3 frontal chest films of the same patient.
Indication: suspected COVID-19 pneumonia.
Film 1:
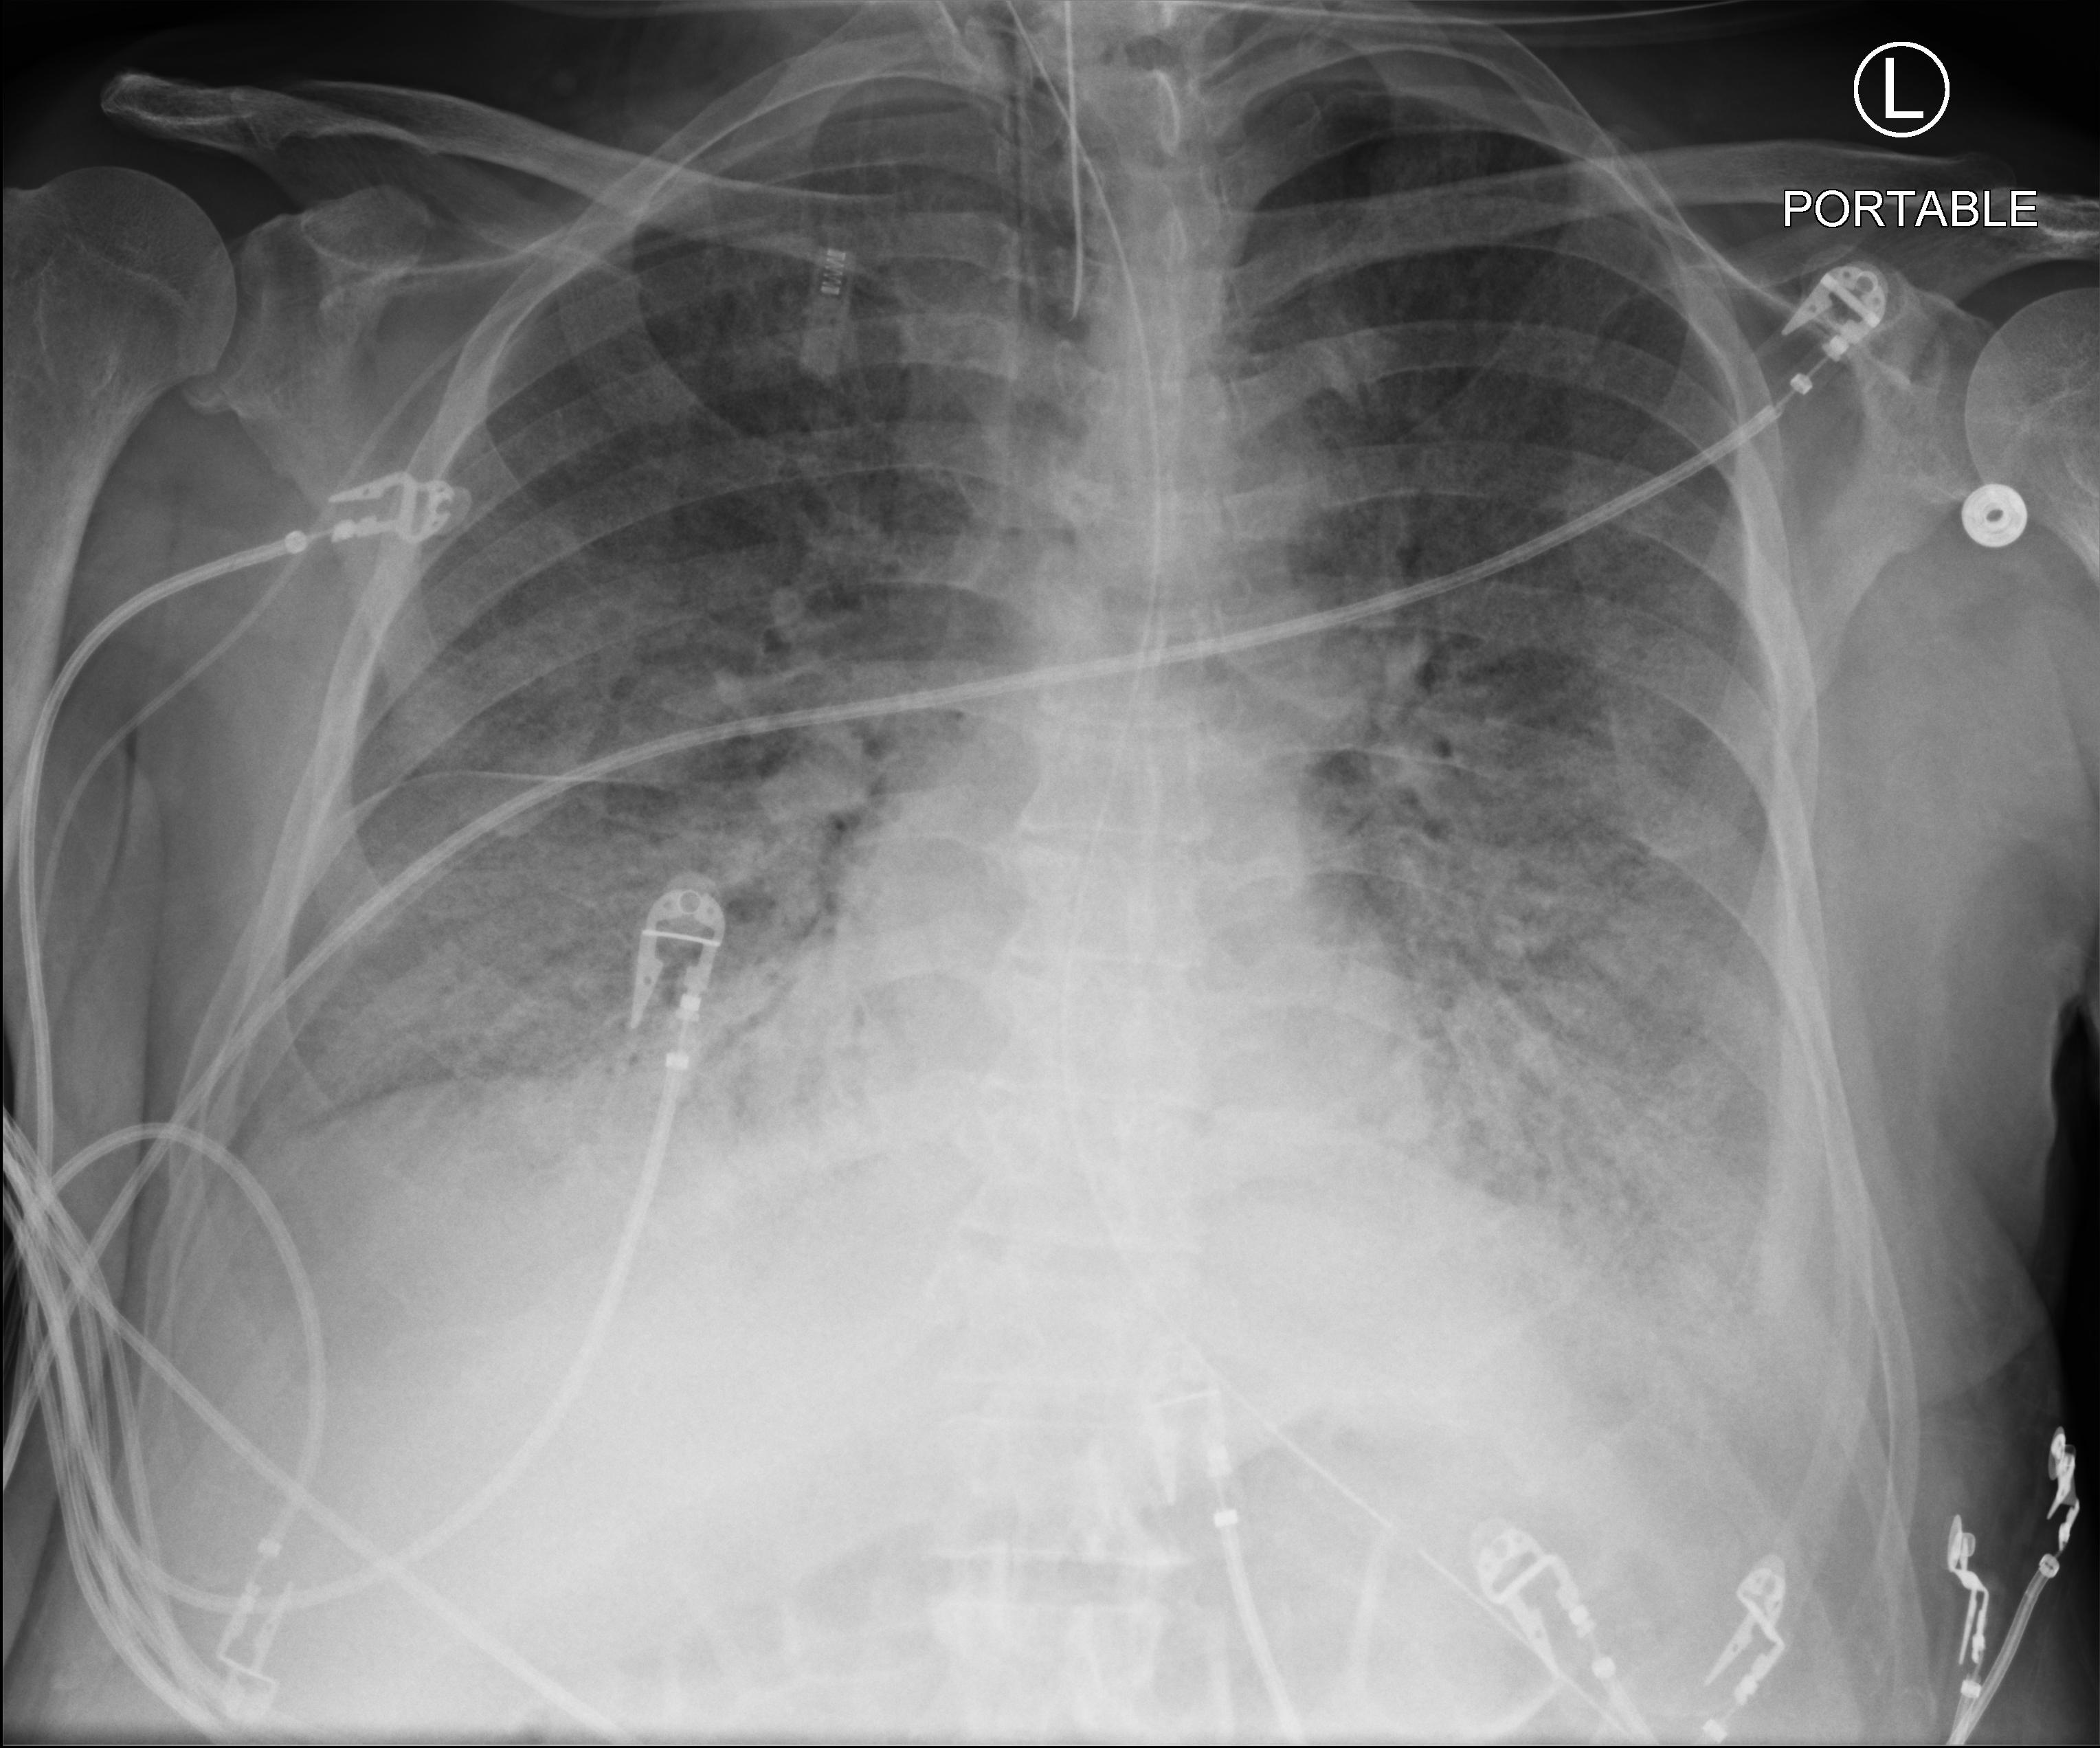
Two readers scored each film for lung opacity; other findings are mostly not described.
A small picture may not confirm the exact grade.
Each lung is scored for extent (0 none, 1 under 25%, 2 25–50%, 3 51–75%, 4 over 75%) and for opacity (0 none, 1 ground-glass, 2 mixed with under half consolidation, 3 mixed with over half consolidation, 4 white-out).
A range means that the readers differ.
Right lung extent 3, opacity 2–3; left lung extent 3, opacity 2–3. Mean totals: extent 6 of 8, opacity 5 of 8.
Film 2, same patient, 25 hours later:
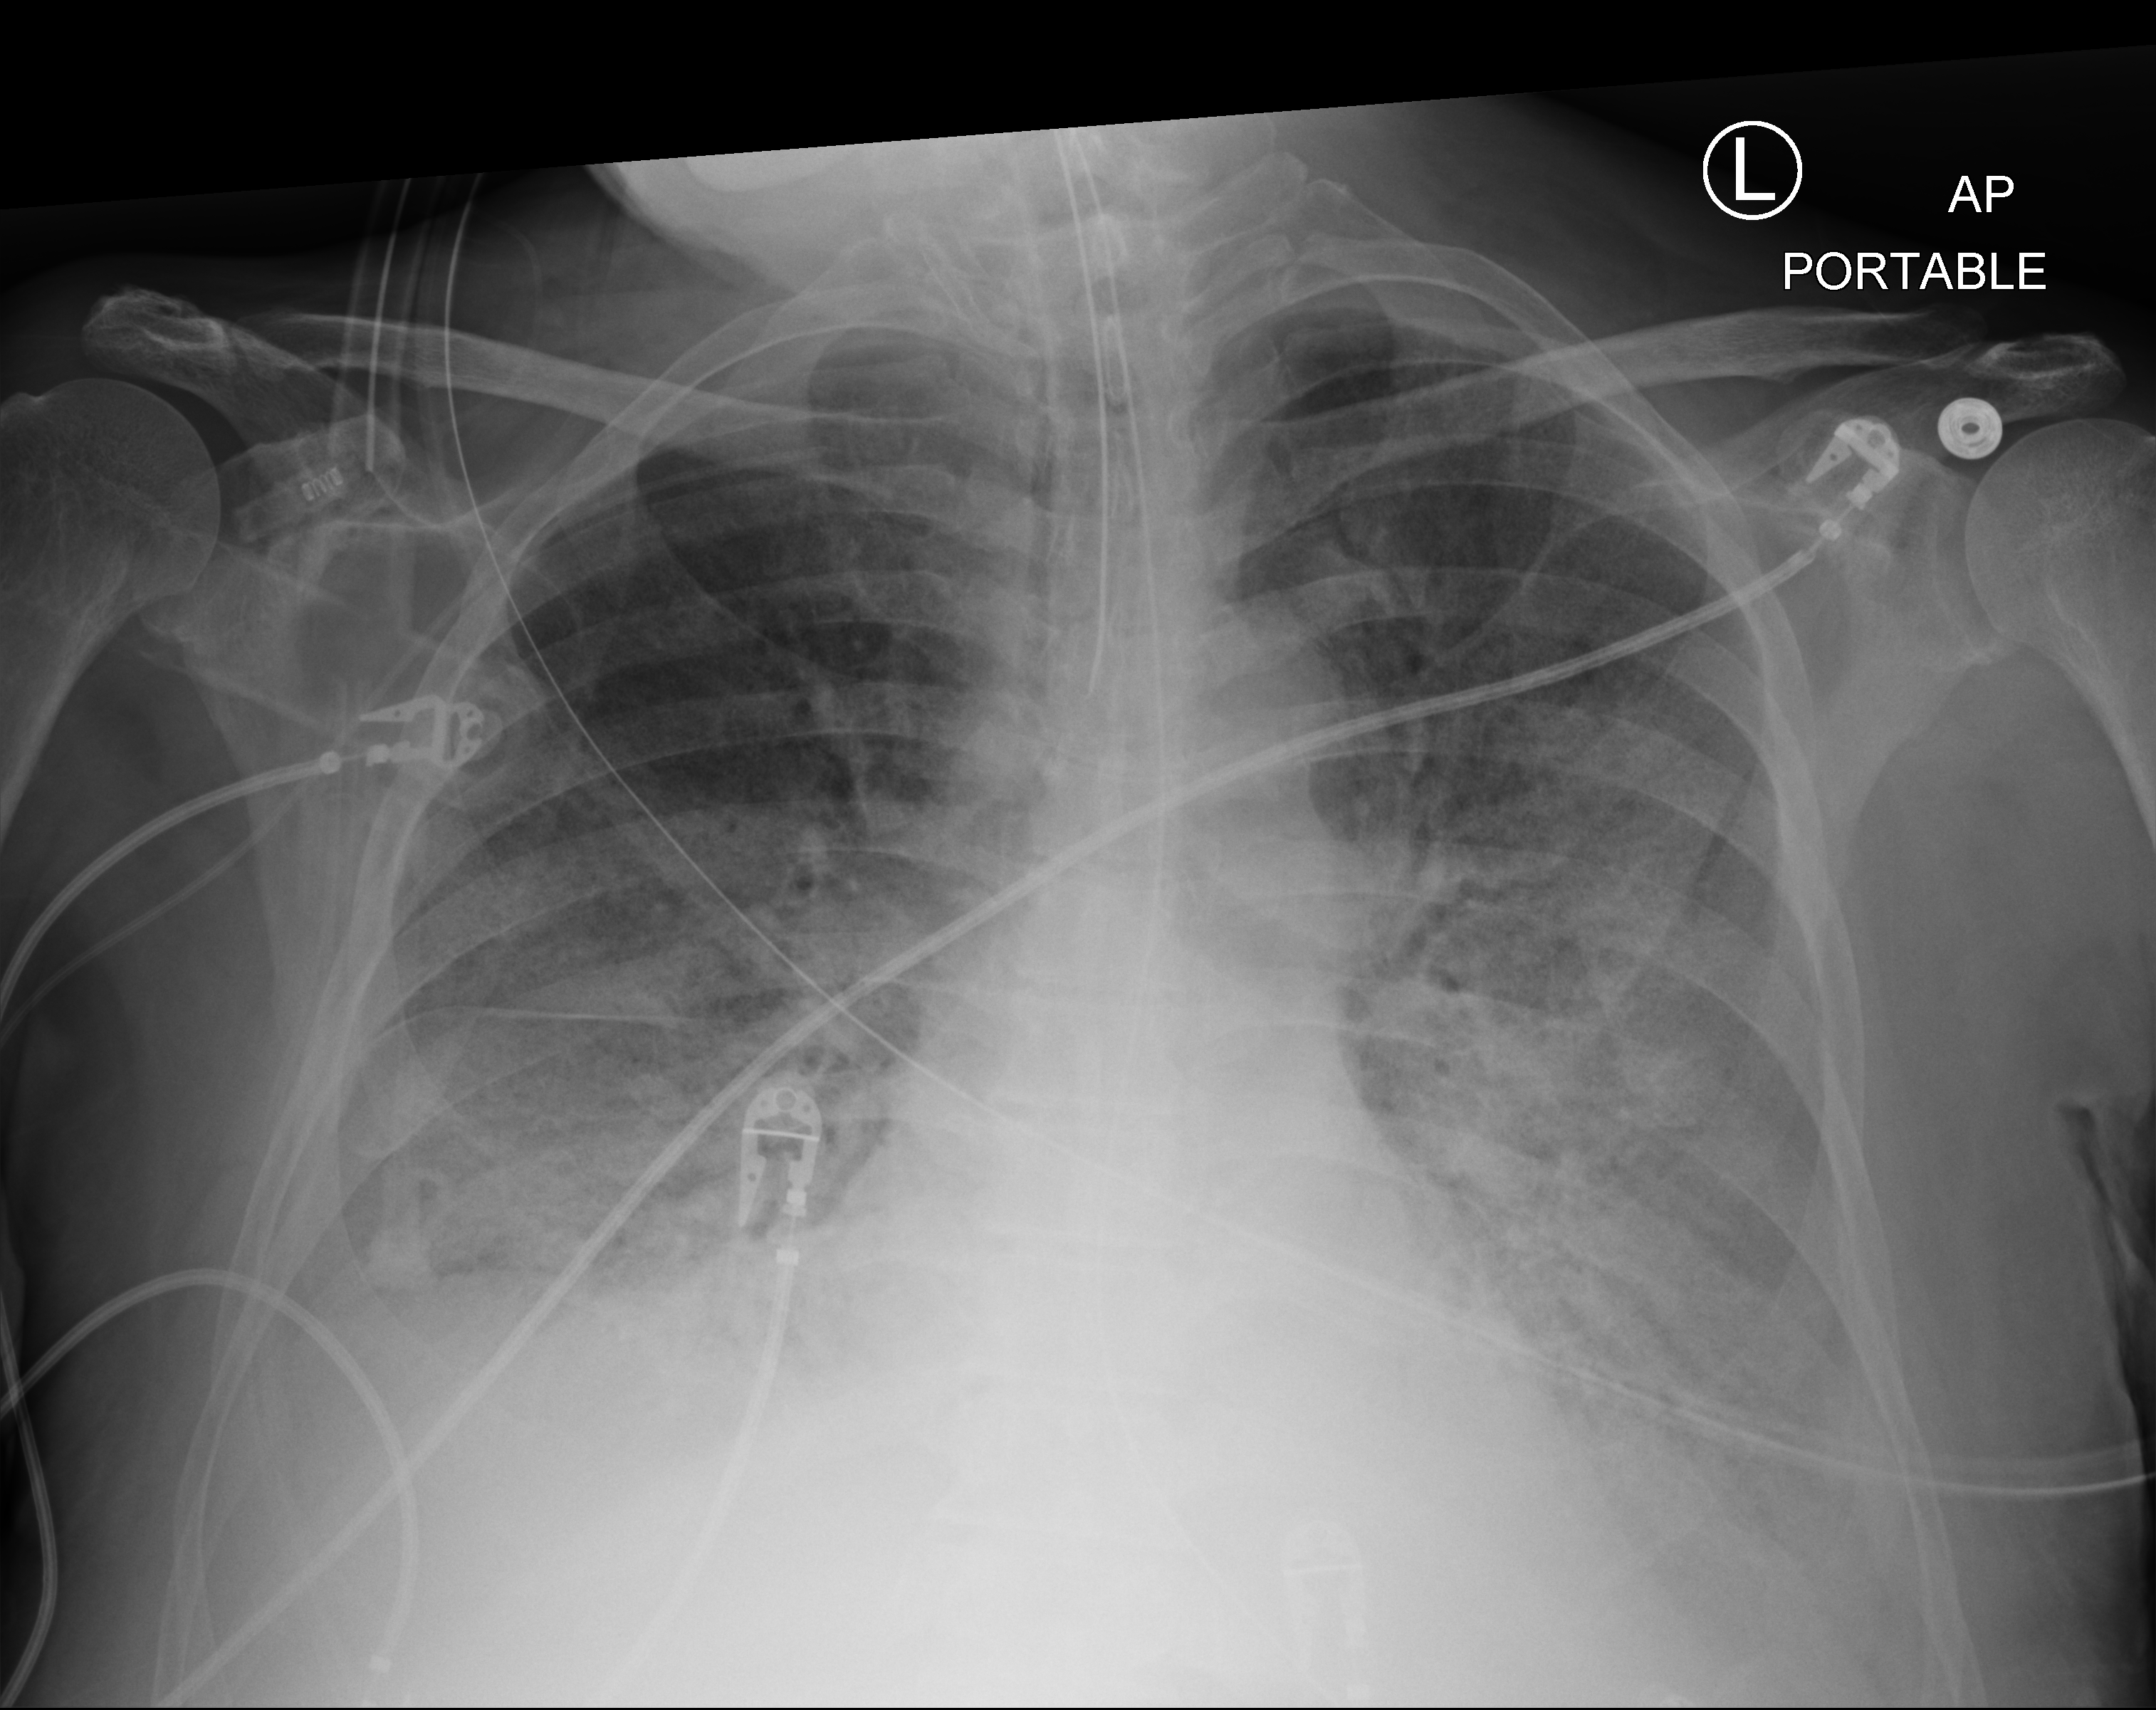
Right lung extent 3, opacity 2–3; left lung extent 3–4, opacity 2–3. Mean totals: extent 6.5 of 8, opacity 5 of 8.
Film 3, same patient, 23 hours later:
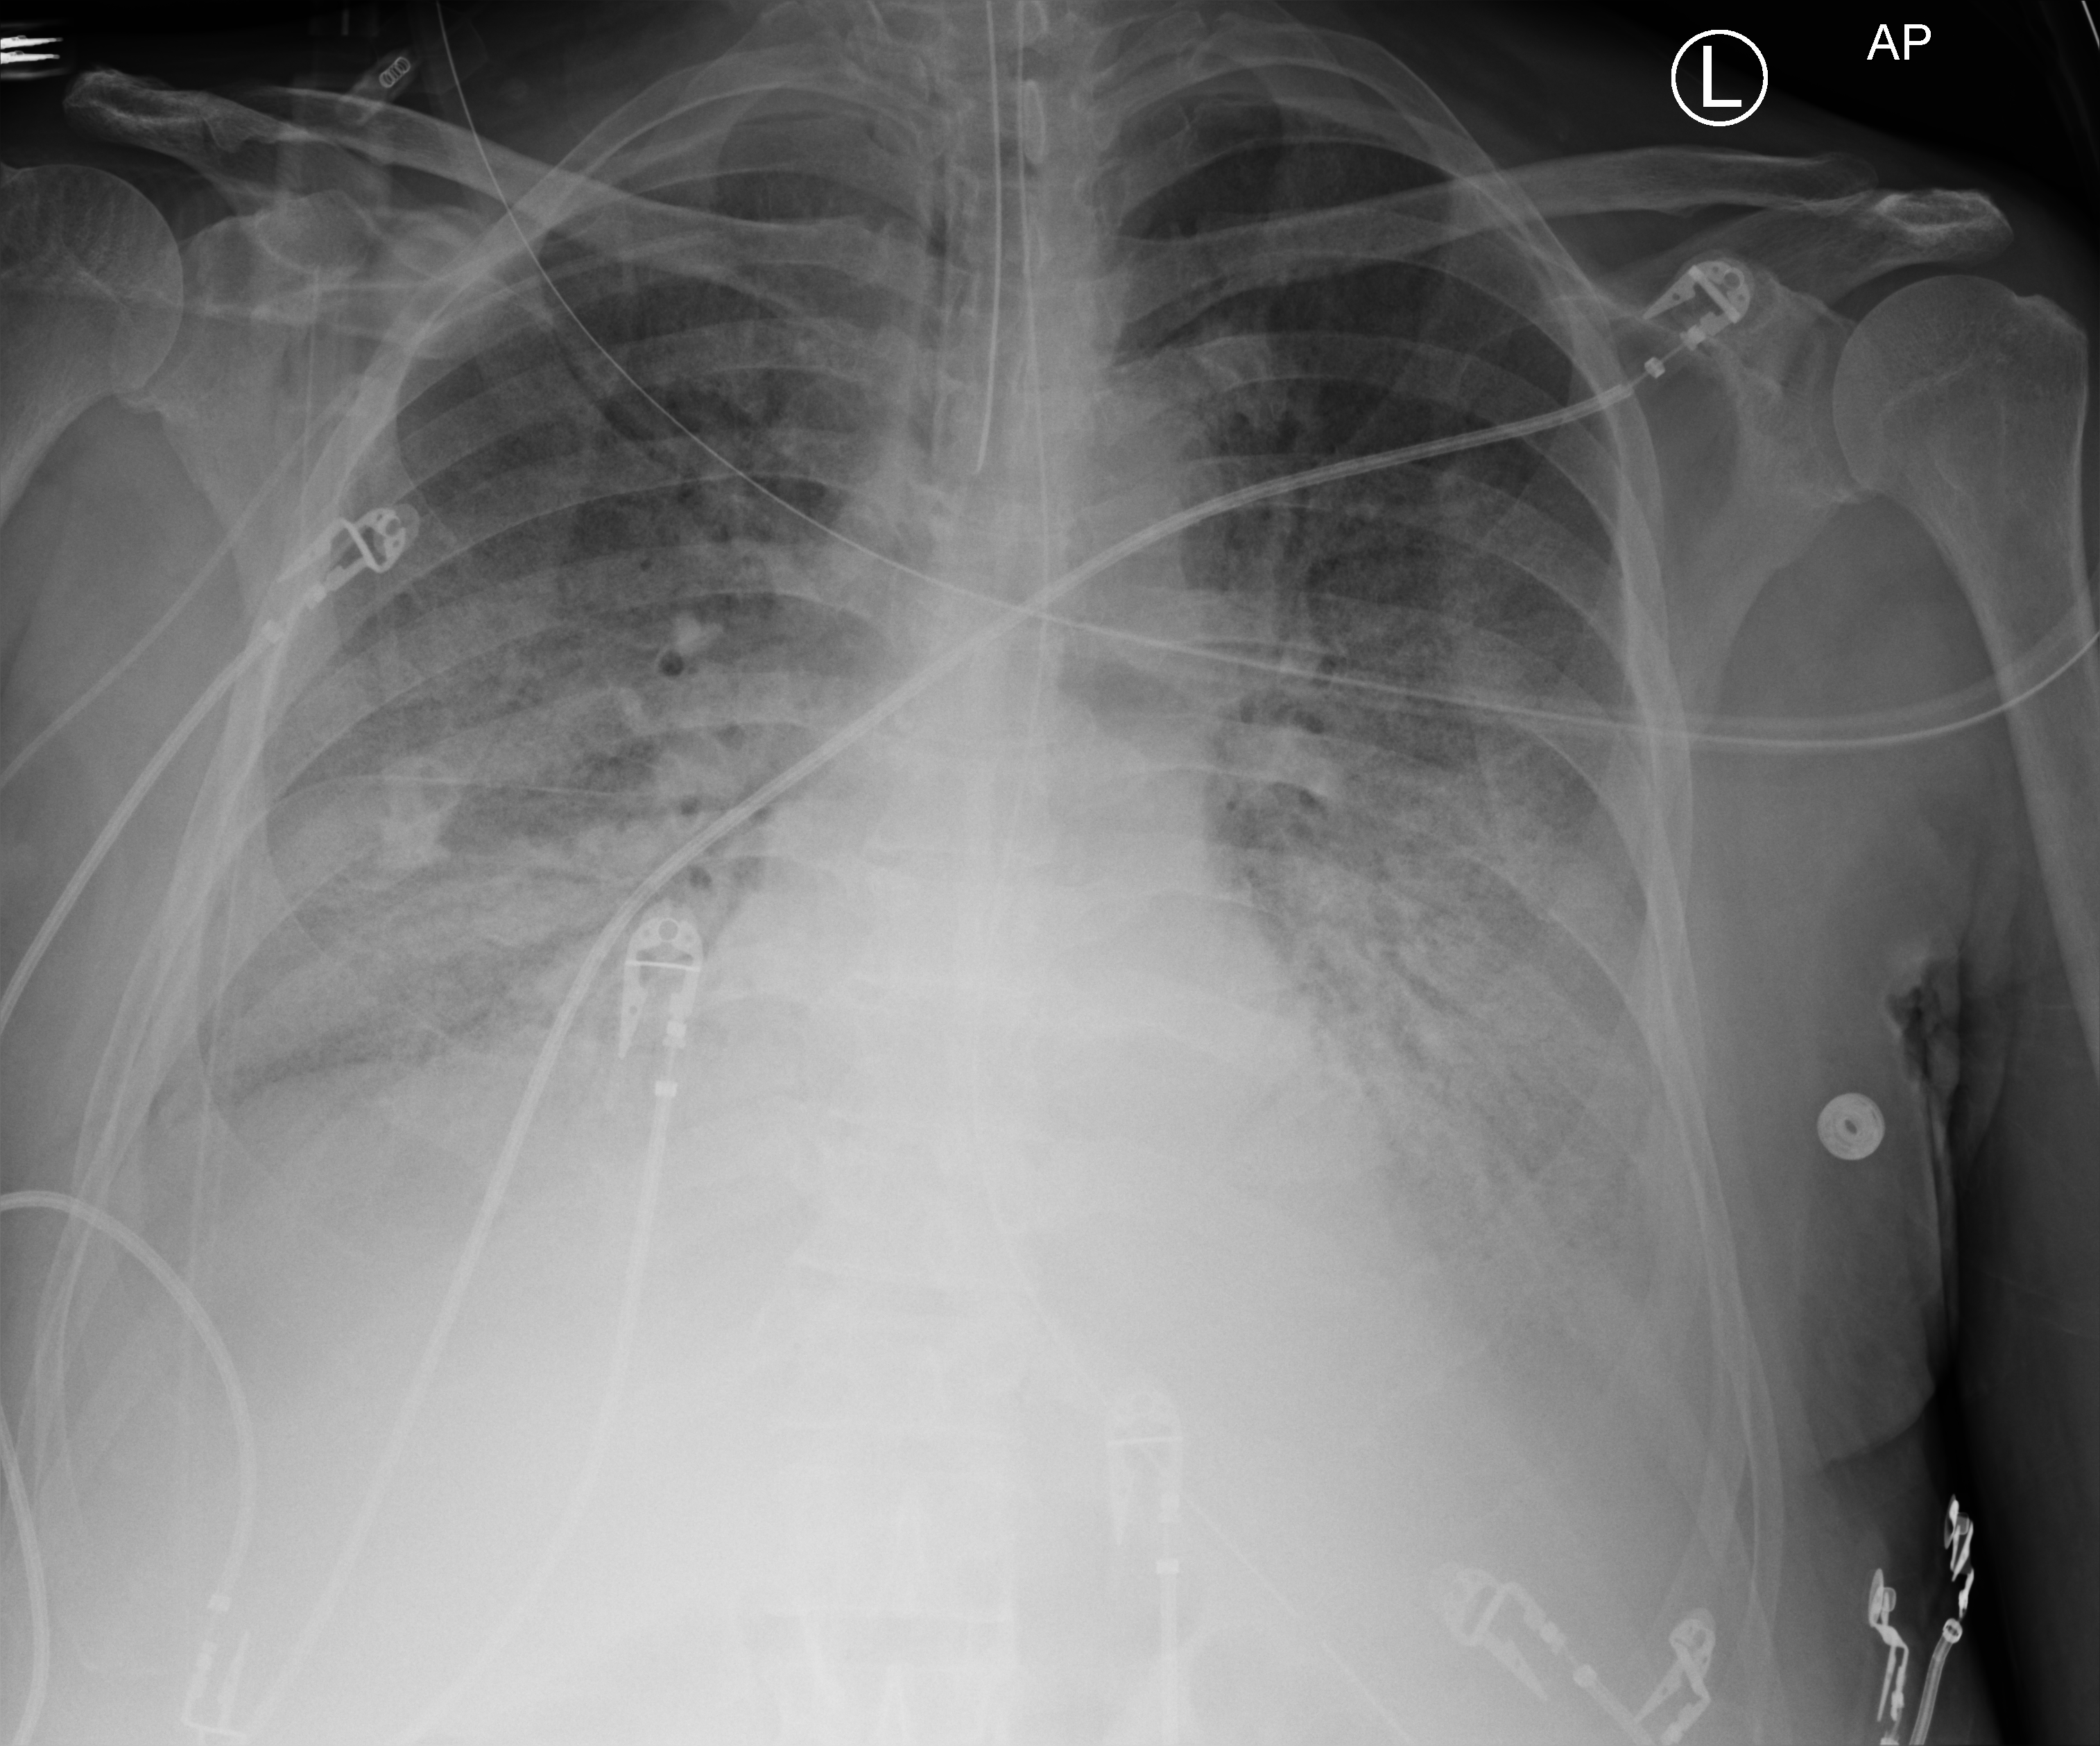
Right lung extent 3, opacity 3; left lung extent 3, opacity 3. Mean totals: extent 6 of 8, opacity 6 of 8.
The first and last films have the same mean total extent, 6 of 8.